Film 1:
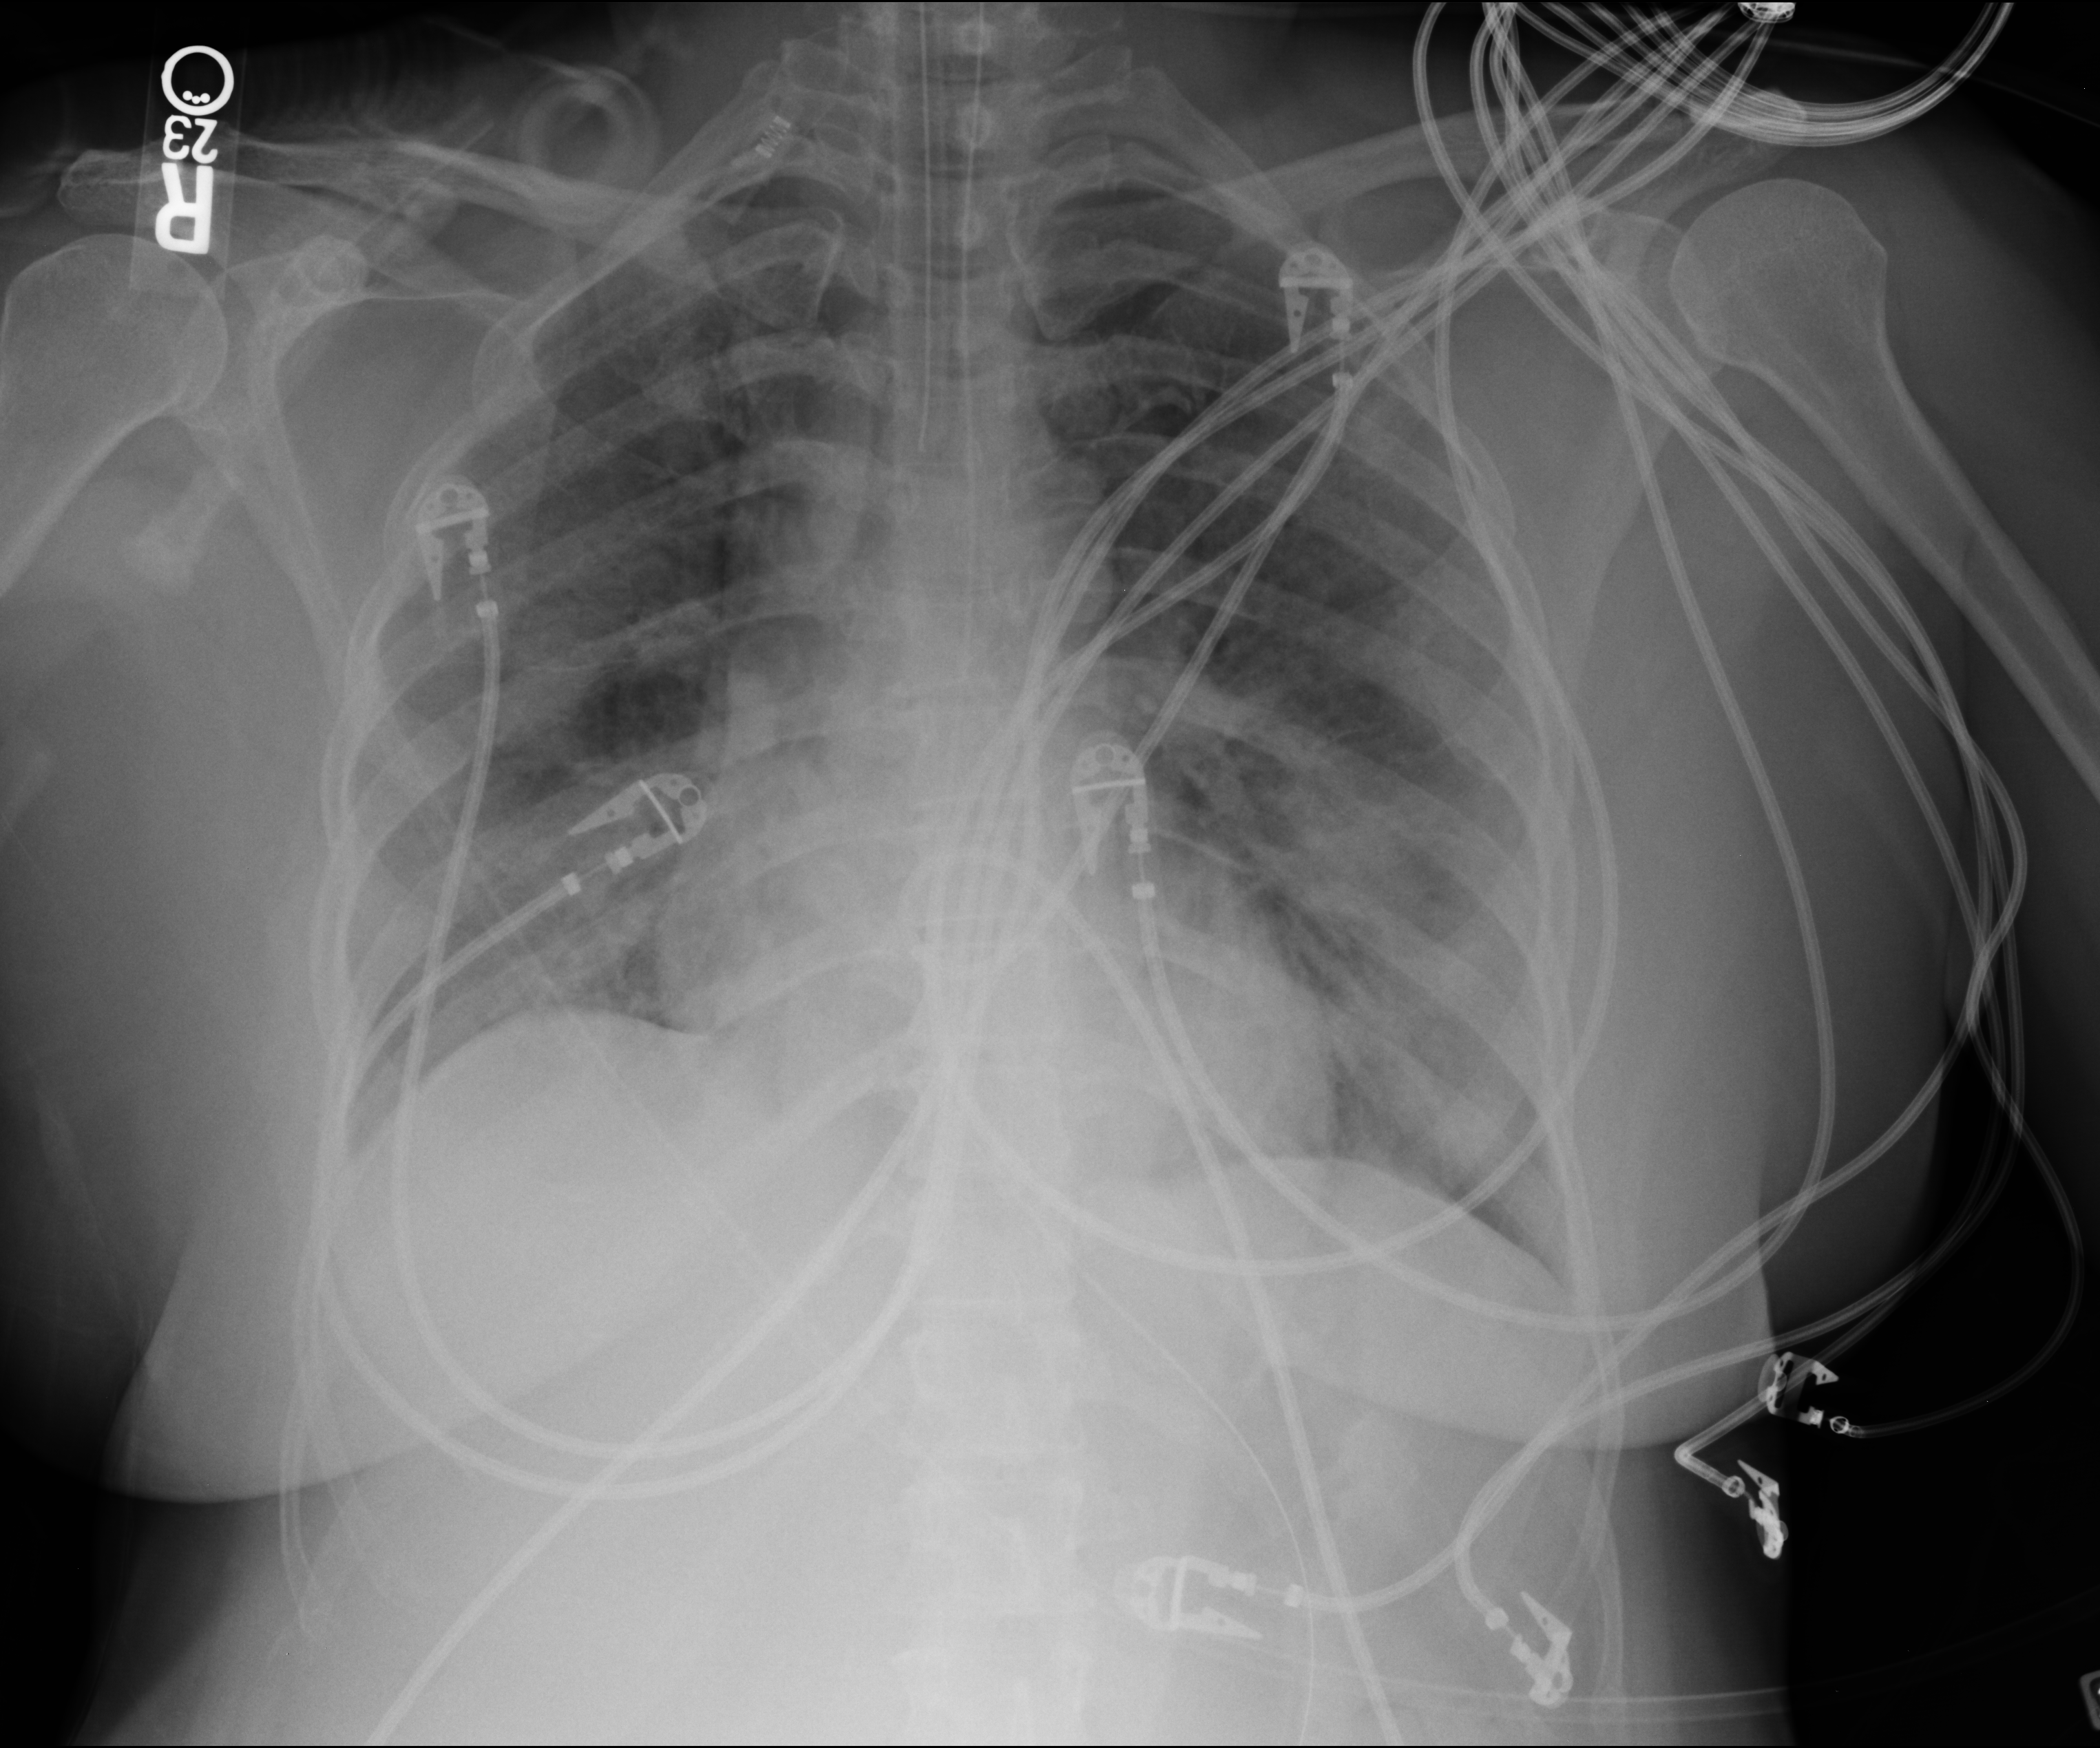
Chest X-ray, frontal view.
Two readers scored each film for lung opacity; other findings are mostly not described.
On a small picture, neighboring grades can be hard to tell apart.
Right lung: mixed opacity, mostly ground-glass, involving 51–100% (readers differ). Left lung: mixed opacity, mostly ground-glass, involving 25–75% (readers differ).
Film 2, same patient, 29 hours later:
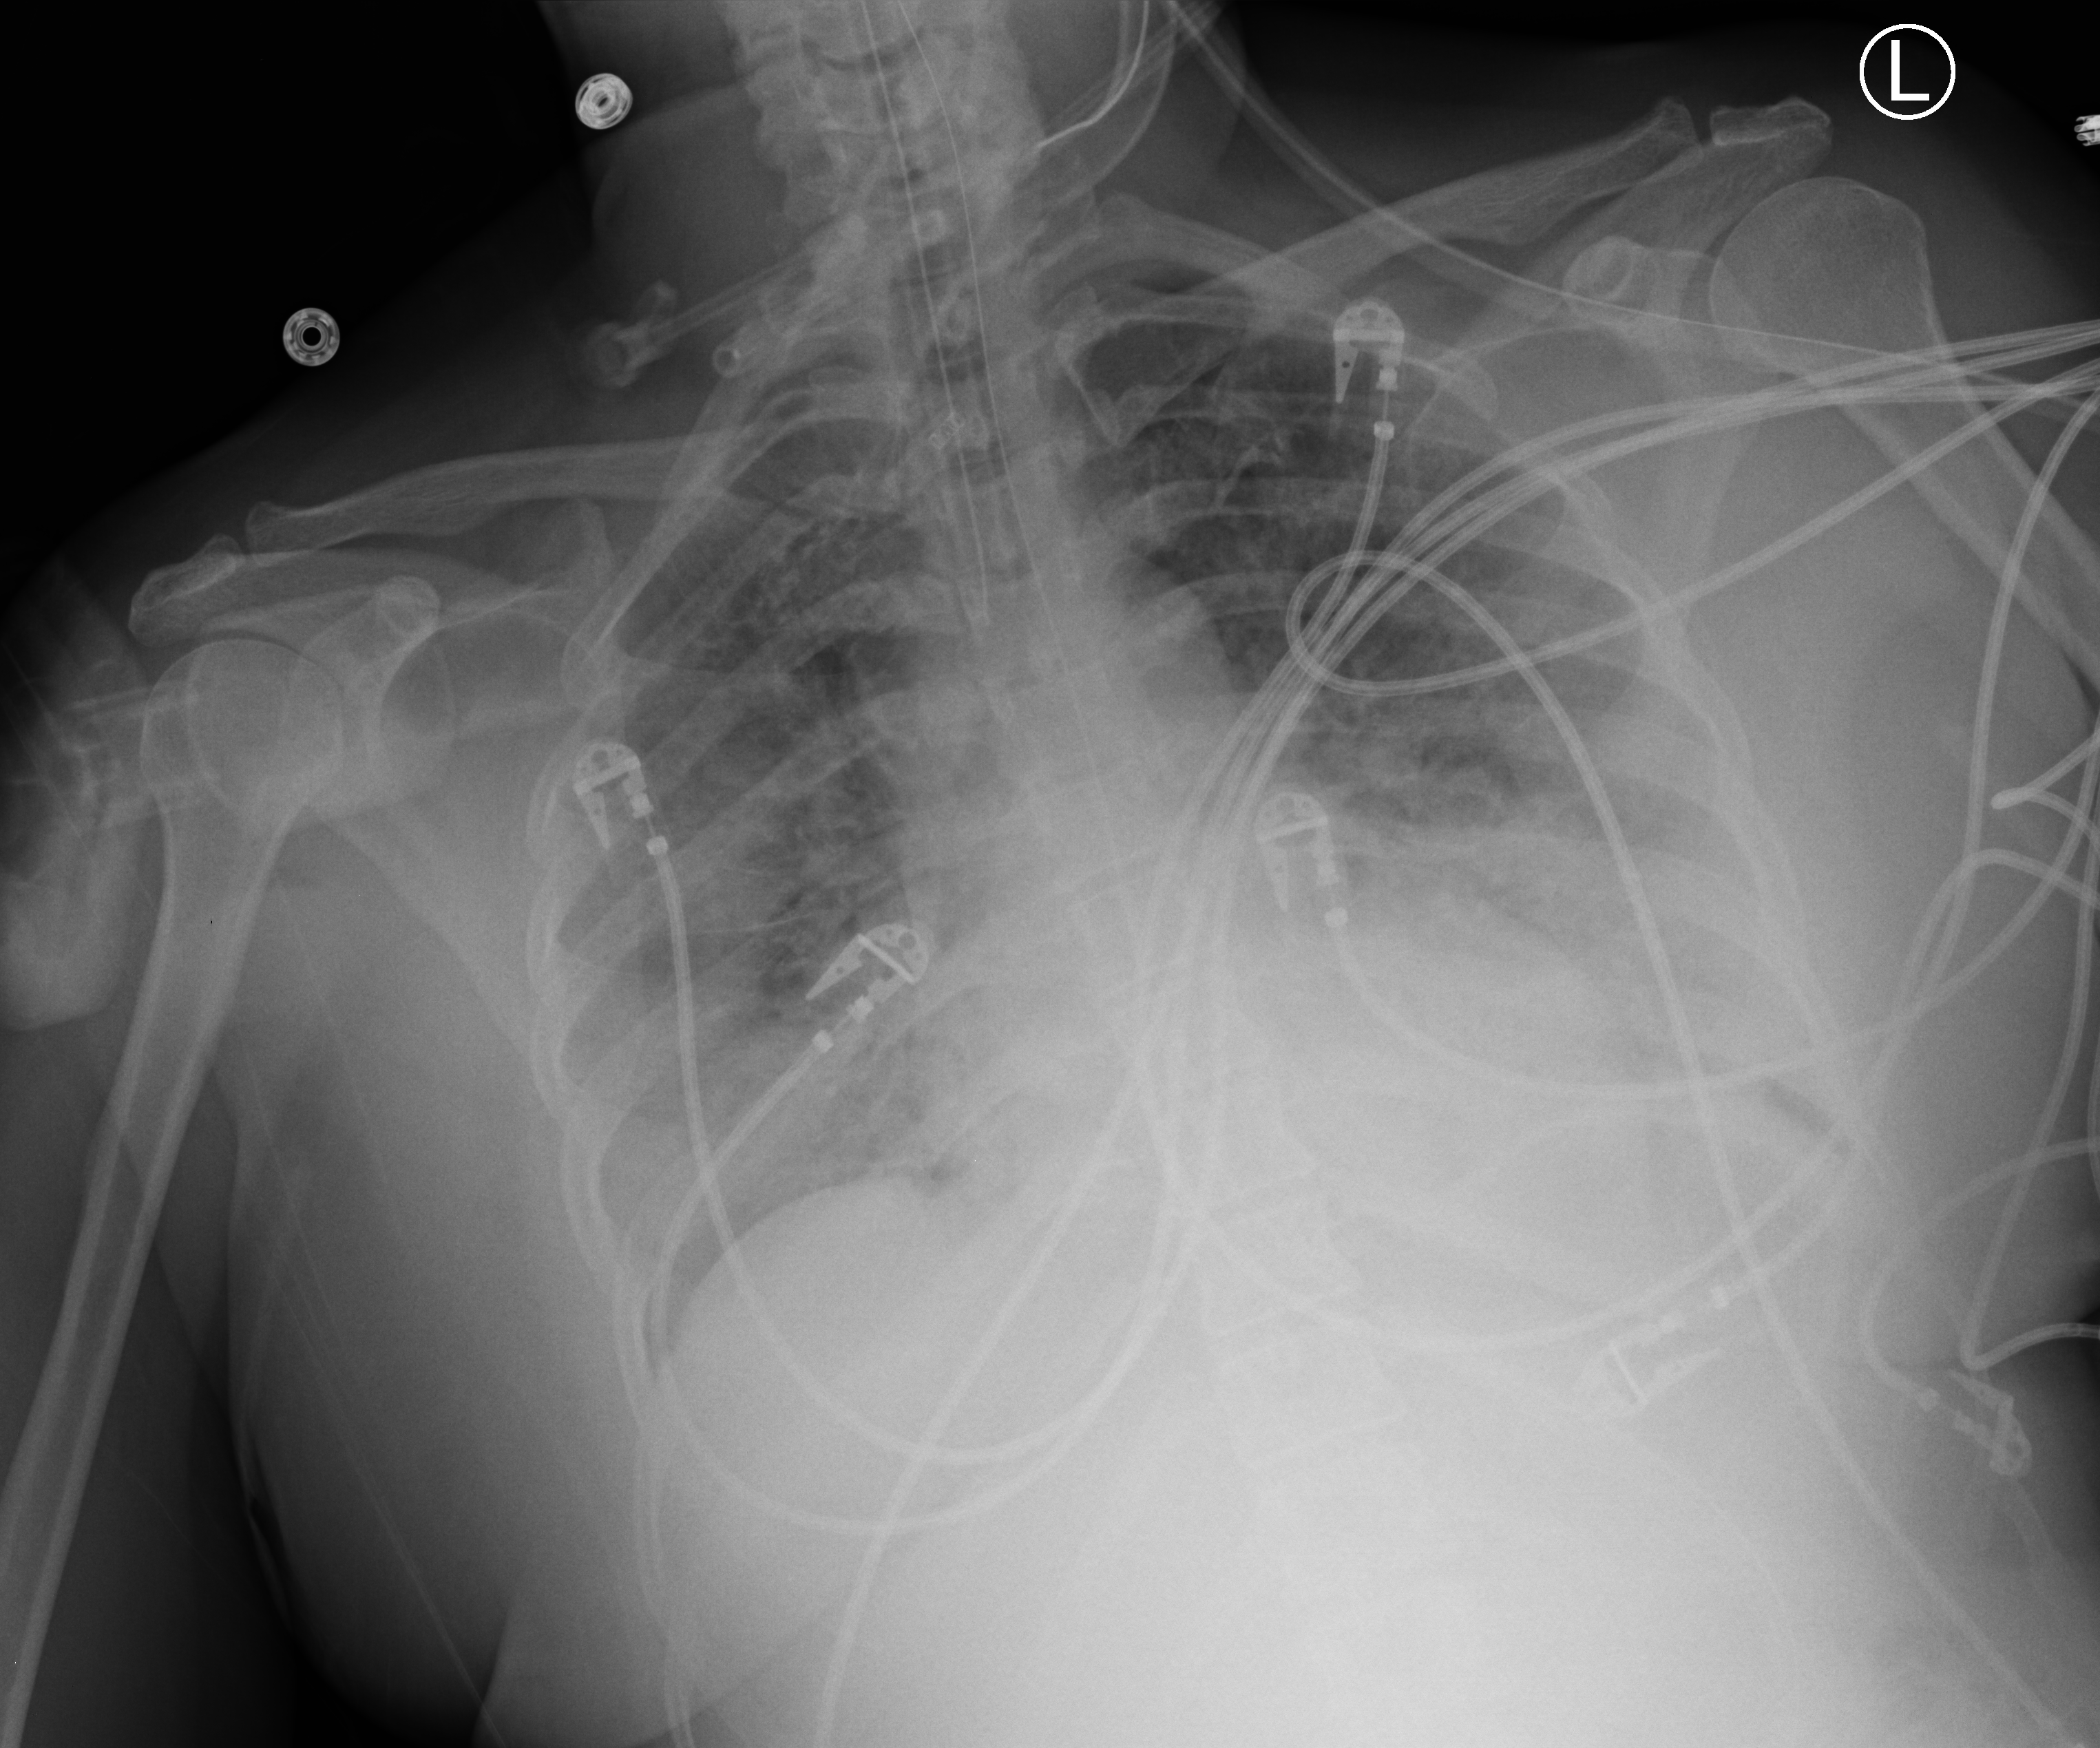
Right lung: mixed opacity, mostly ground-glass, involving over 75%. Left lung: mixed opacity, mostly ground-glass, involving 51–75%.
Mean total extent rose from 6 of 8 on the first film to 7 on the last.